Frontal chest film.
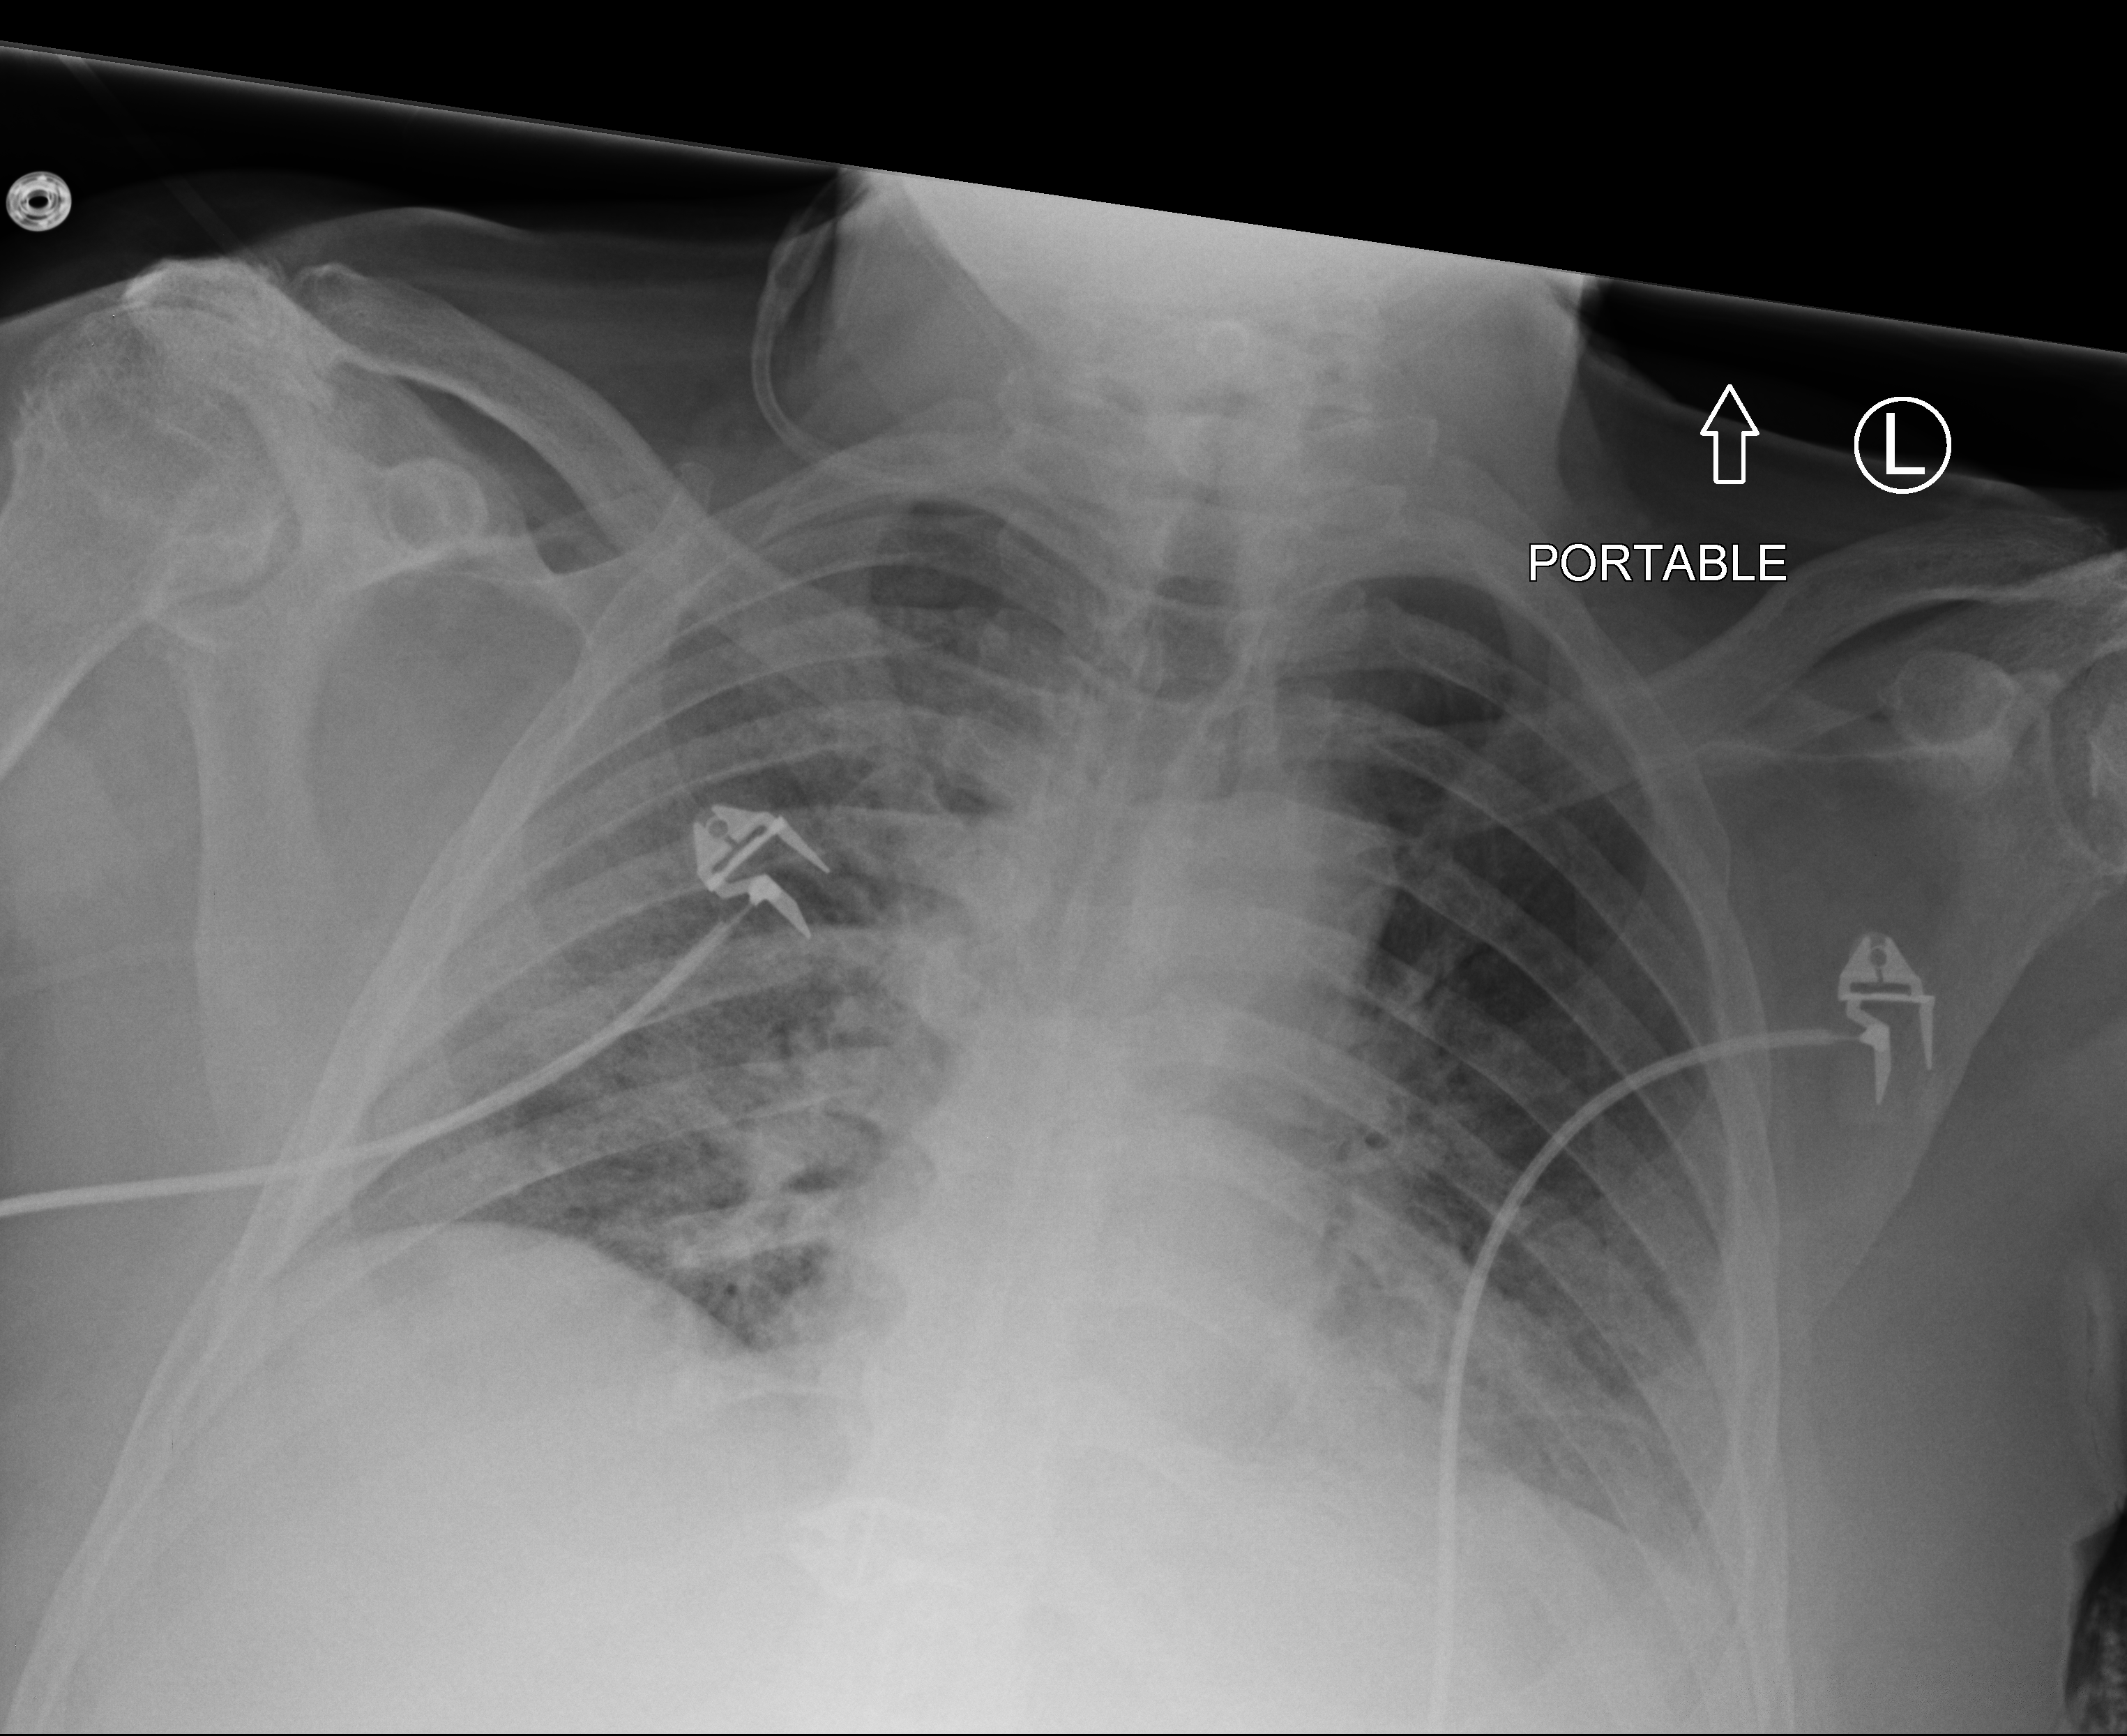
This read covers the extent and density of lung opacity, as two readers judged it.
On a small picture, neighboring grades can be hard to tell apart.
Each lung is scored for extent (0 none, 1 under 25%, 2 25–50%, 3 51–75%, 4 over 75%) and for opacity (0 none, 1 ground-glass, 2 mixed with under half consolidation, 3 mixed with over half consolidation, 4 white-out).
Reader 1: extent right 3, left 2 (total 5); opacity right 1, left 1 (total 2).
Reader 2: extent right 4, left 2 (total 6); opacity right 1, left 1 (total 2).